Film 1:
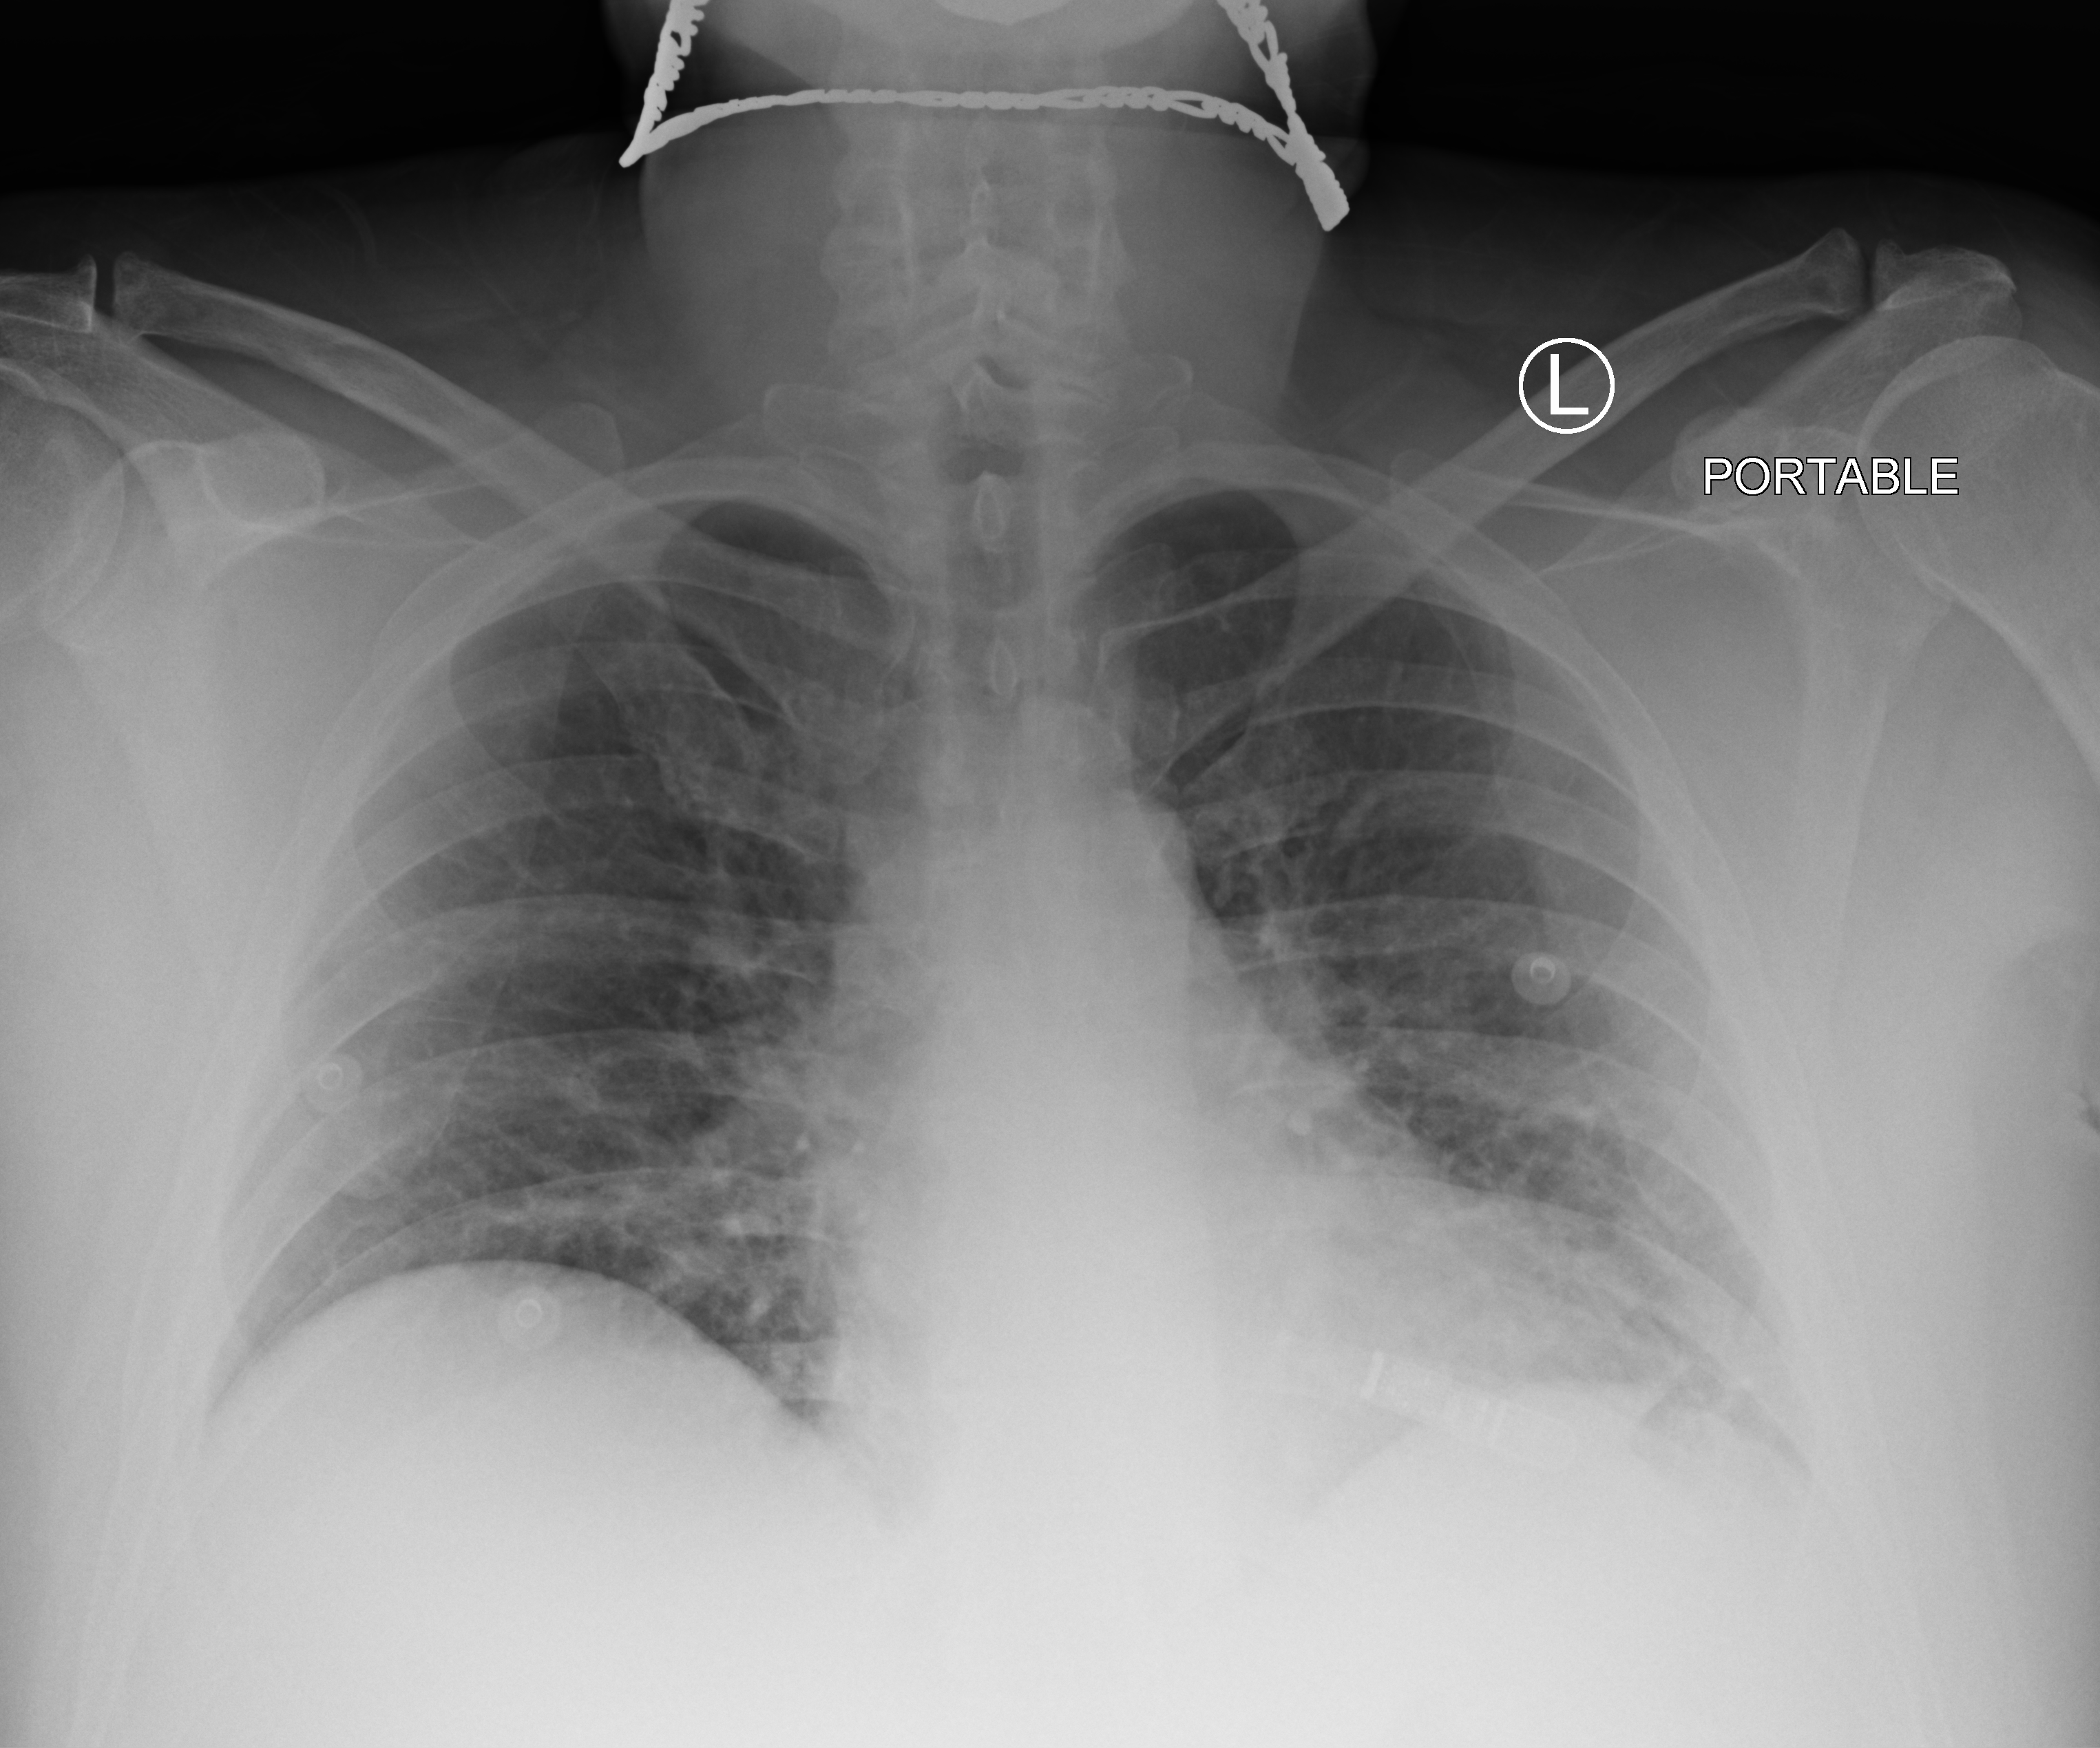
Frontal chest radiograph.
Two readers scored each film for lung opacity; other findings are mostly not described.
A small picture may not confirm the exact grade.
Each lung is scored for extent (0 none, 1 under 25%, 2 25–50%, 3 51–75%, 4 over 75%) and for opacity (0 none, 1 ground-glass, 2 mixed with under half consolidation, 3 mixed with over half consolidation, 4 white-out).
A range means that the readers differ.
Right lung extent 1, opacity 1; left lung extent 1–2, opacity 1. Mean totals: extent 2.5 of 8, opacity 2 of 8.
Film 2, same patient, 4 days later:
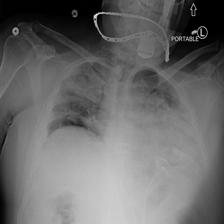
Right lung extent 4, opacity 2; left lung extent 4, opacity 2. Mean totals: extent 8 of 8, opacity 4 of 8.
From the first film to the last, mean total extent rose from 2.5 to 8 of 8.